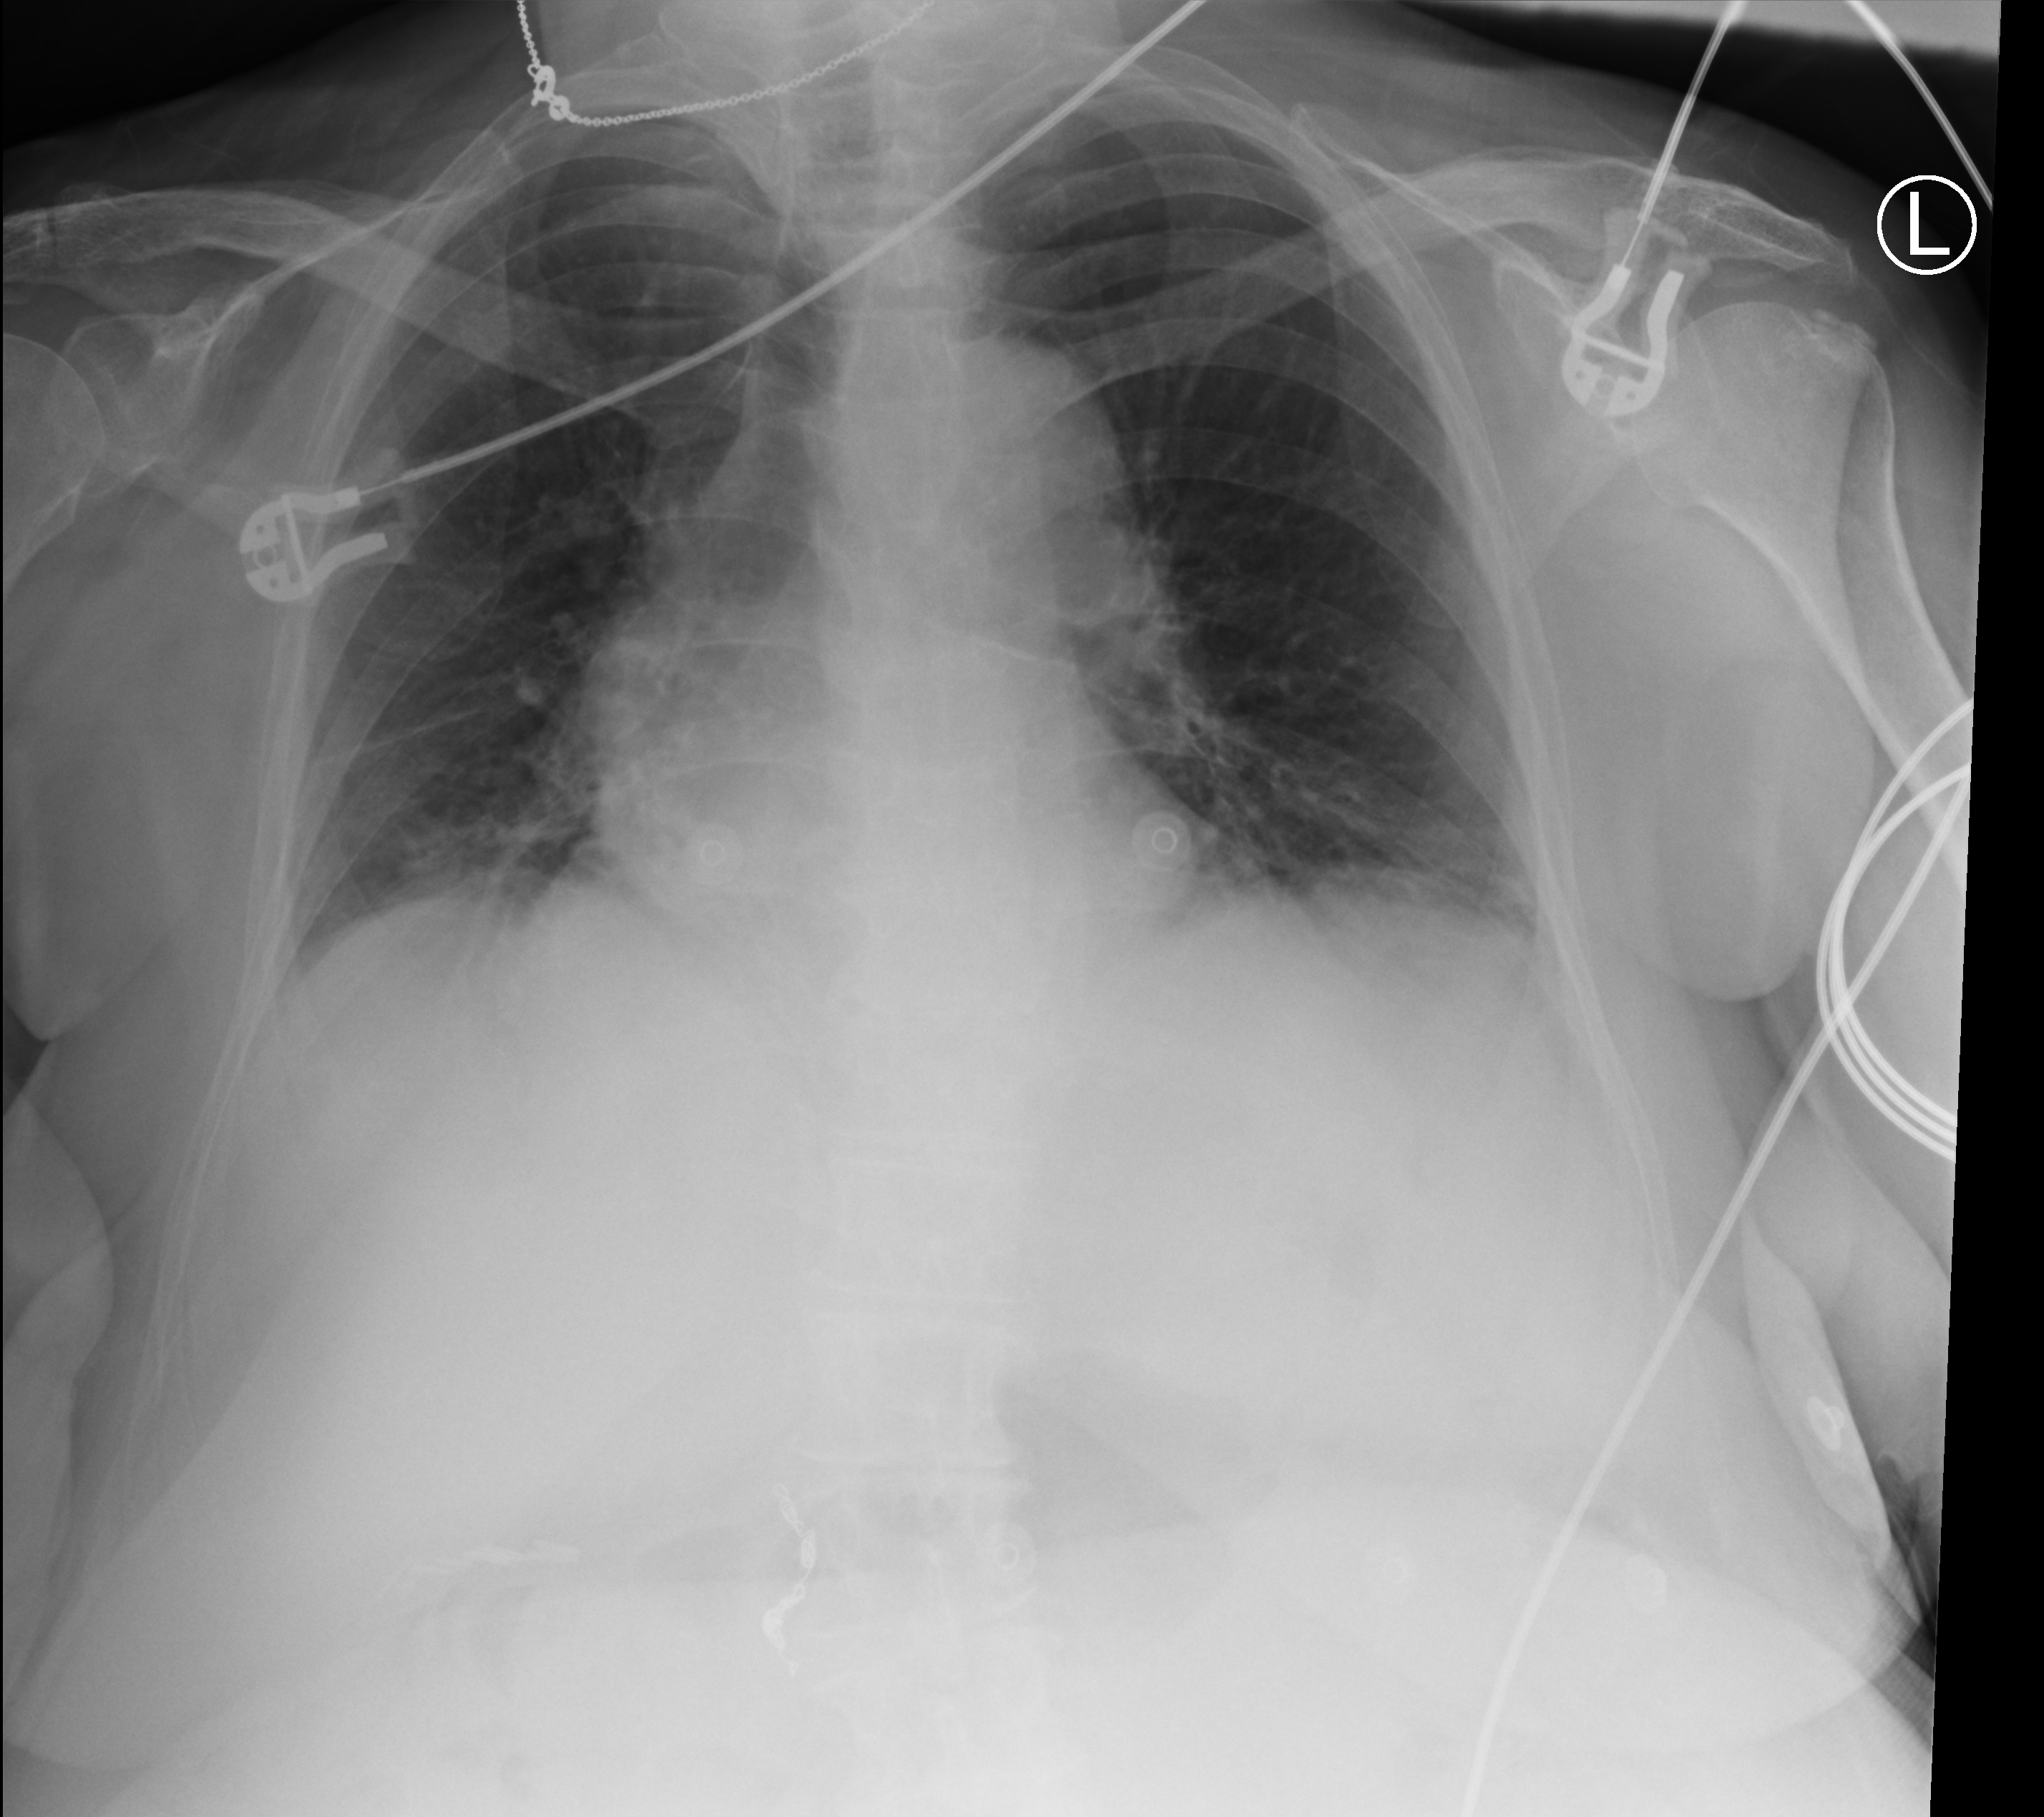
Frontal chest film.
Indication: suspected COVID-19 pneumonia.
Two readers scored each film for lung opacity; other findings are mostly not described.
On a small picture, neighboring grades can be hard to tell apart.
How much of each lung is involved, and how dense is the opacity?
Right lung: clear to one reader; ground-glass opacity involving under 25% to the other. Left lung: clear to one reader; ground-glass opacity involving under 25% to the other.
Note: bibasilar subsegmental atelectasis.